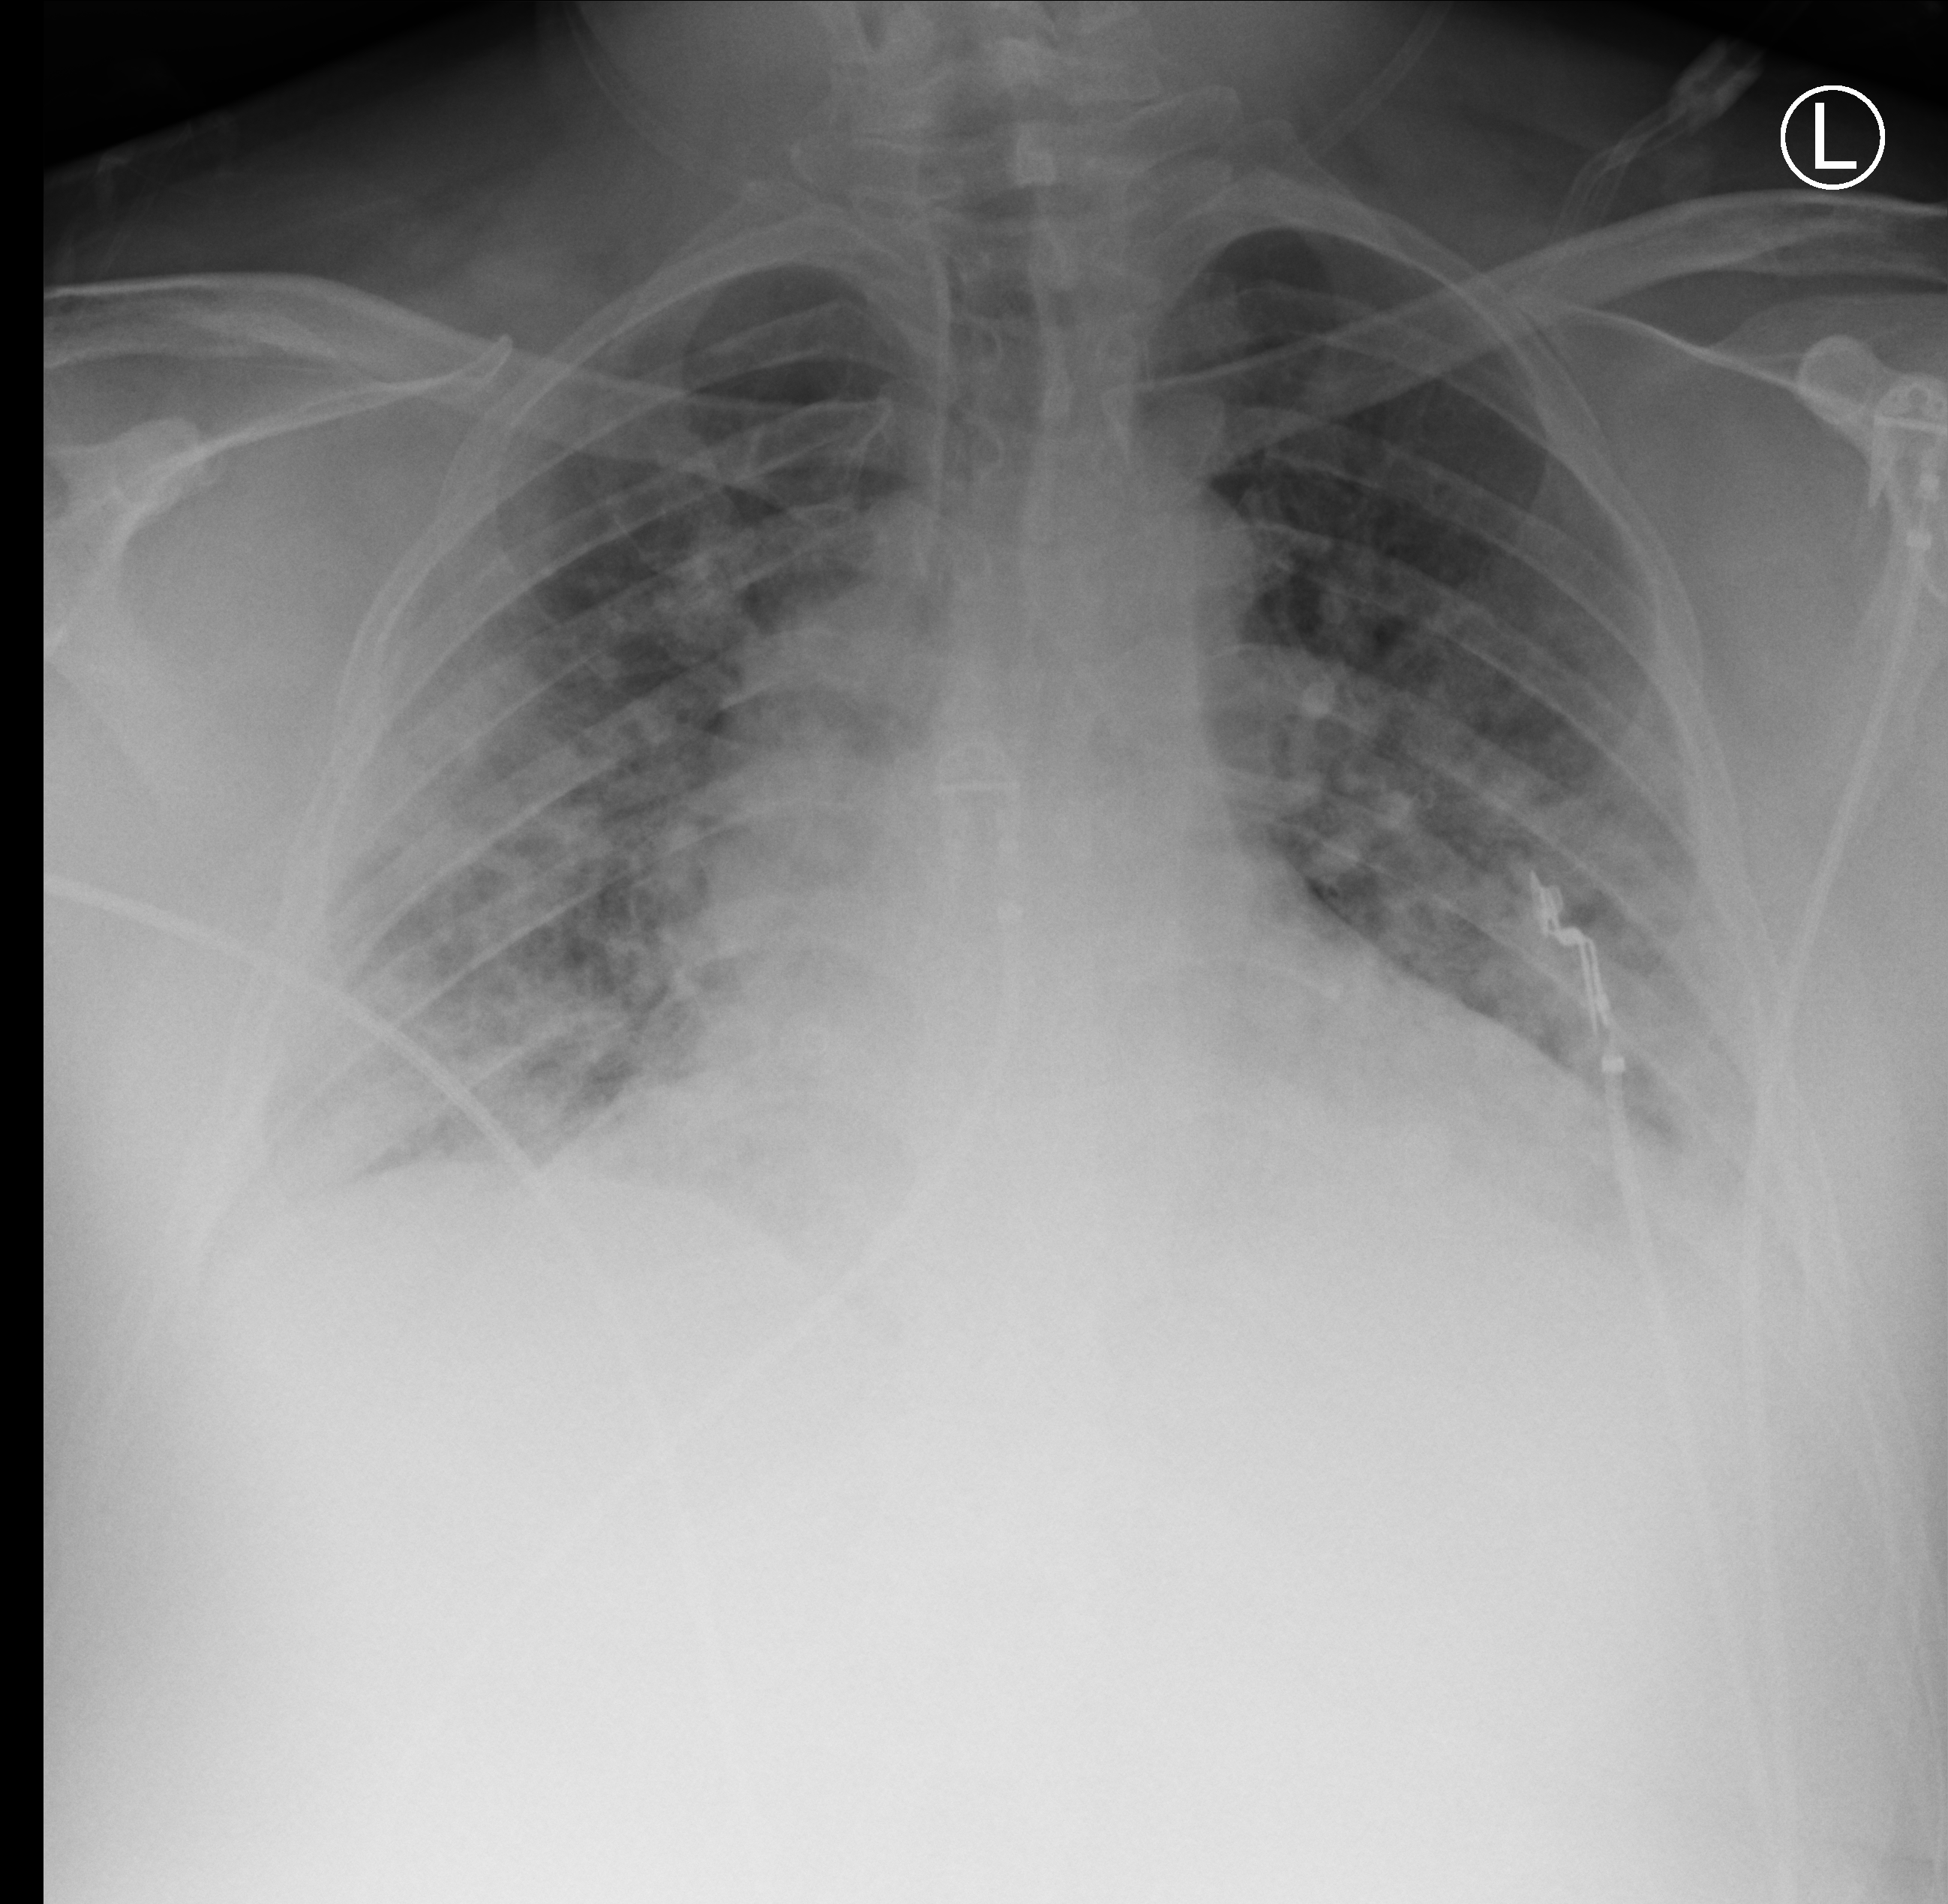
Frontal chest radiograph.
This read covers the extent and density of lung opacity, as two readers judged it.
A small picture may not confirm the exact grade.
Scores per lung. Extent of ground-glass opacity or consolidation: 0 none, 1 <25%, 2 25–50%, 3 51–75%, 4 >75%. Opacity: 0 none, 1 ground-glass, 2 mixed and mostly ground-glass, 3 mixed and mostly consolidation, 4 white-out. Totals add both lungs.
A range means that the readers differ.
Right lung extent 3, opacity 2; left lung extent 3, opacity 1–2. Mean totals: extent 6 of 8, opacity 3.5 of 8.